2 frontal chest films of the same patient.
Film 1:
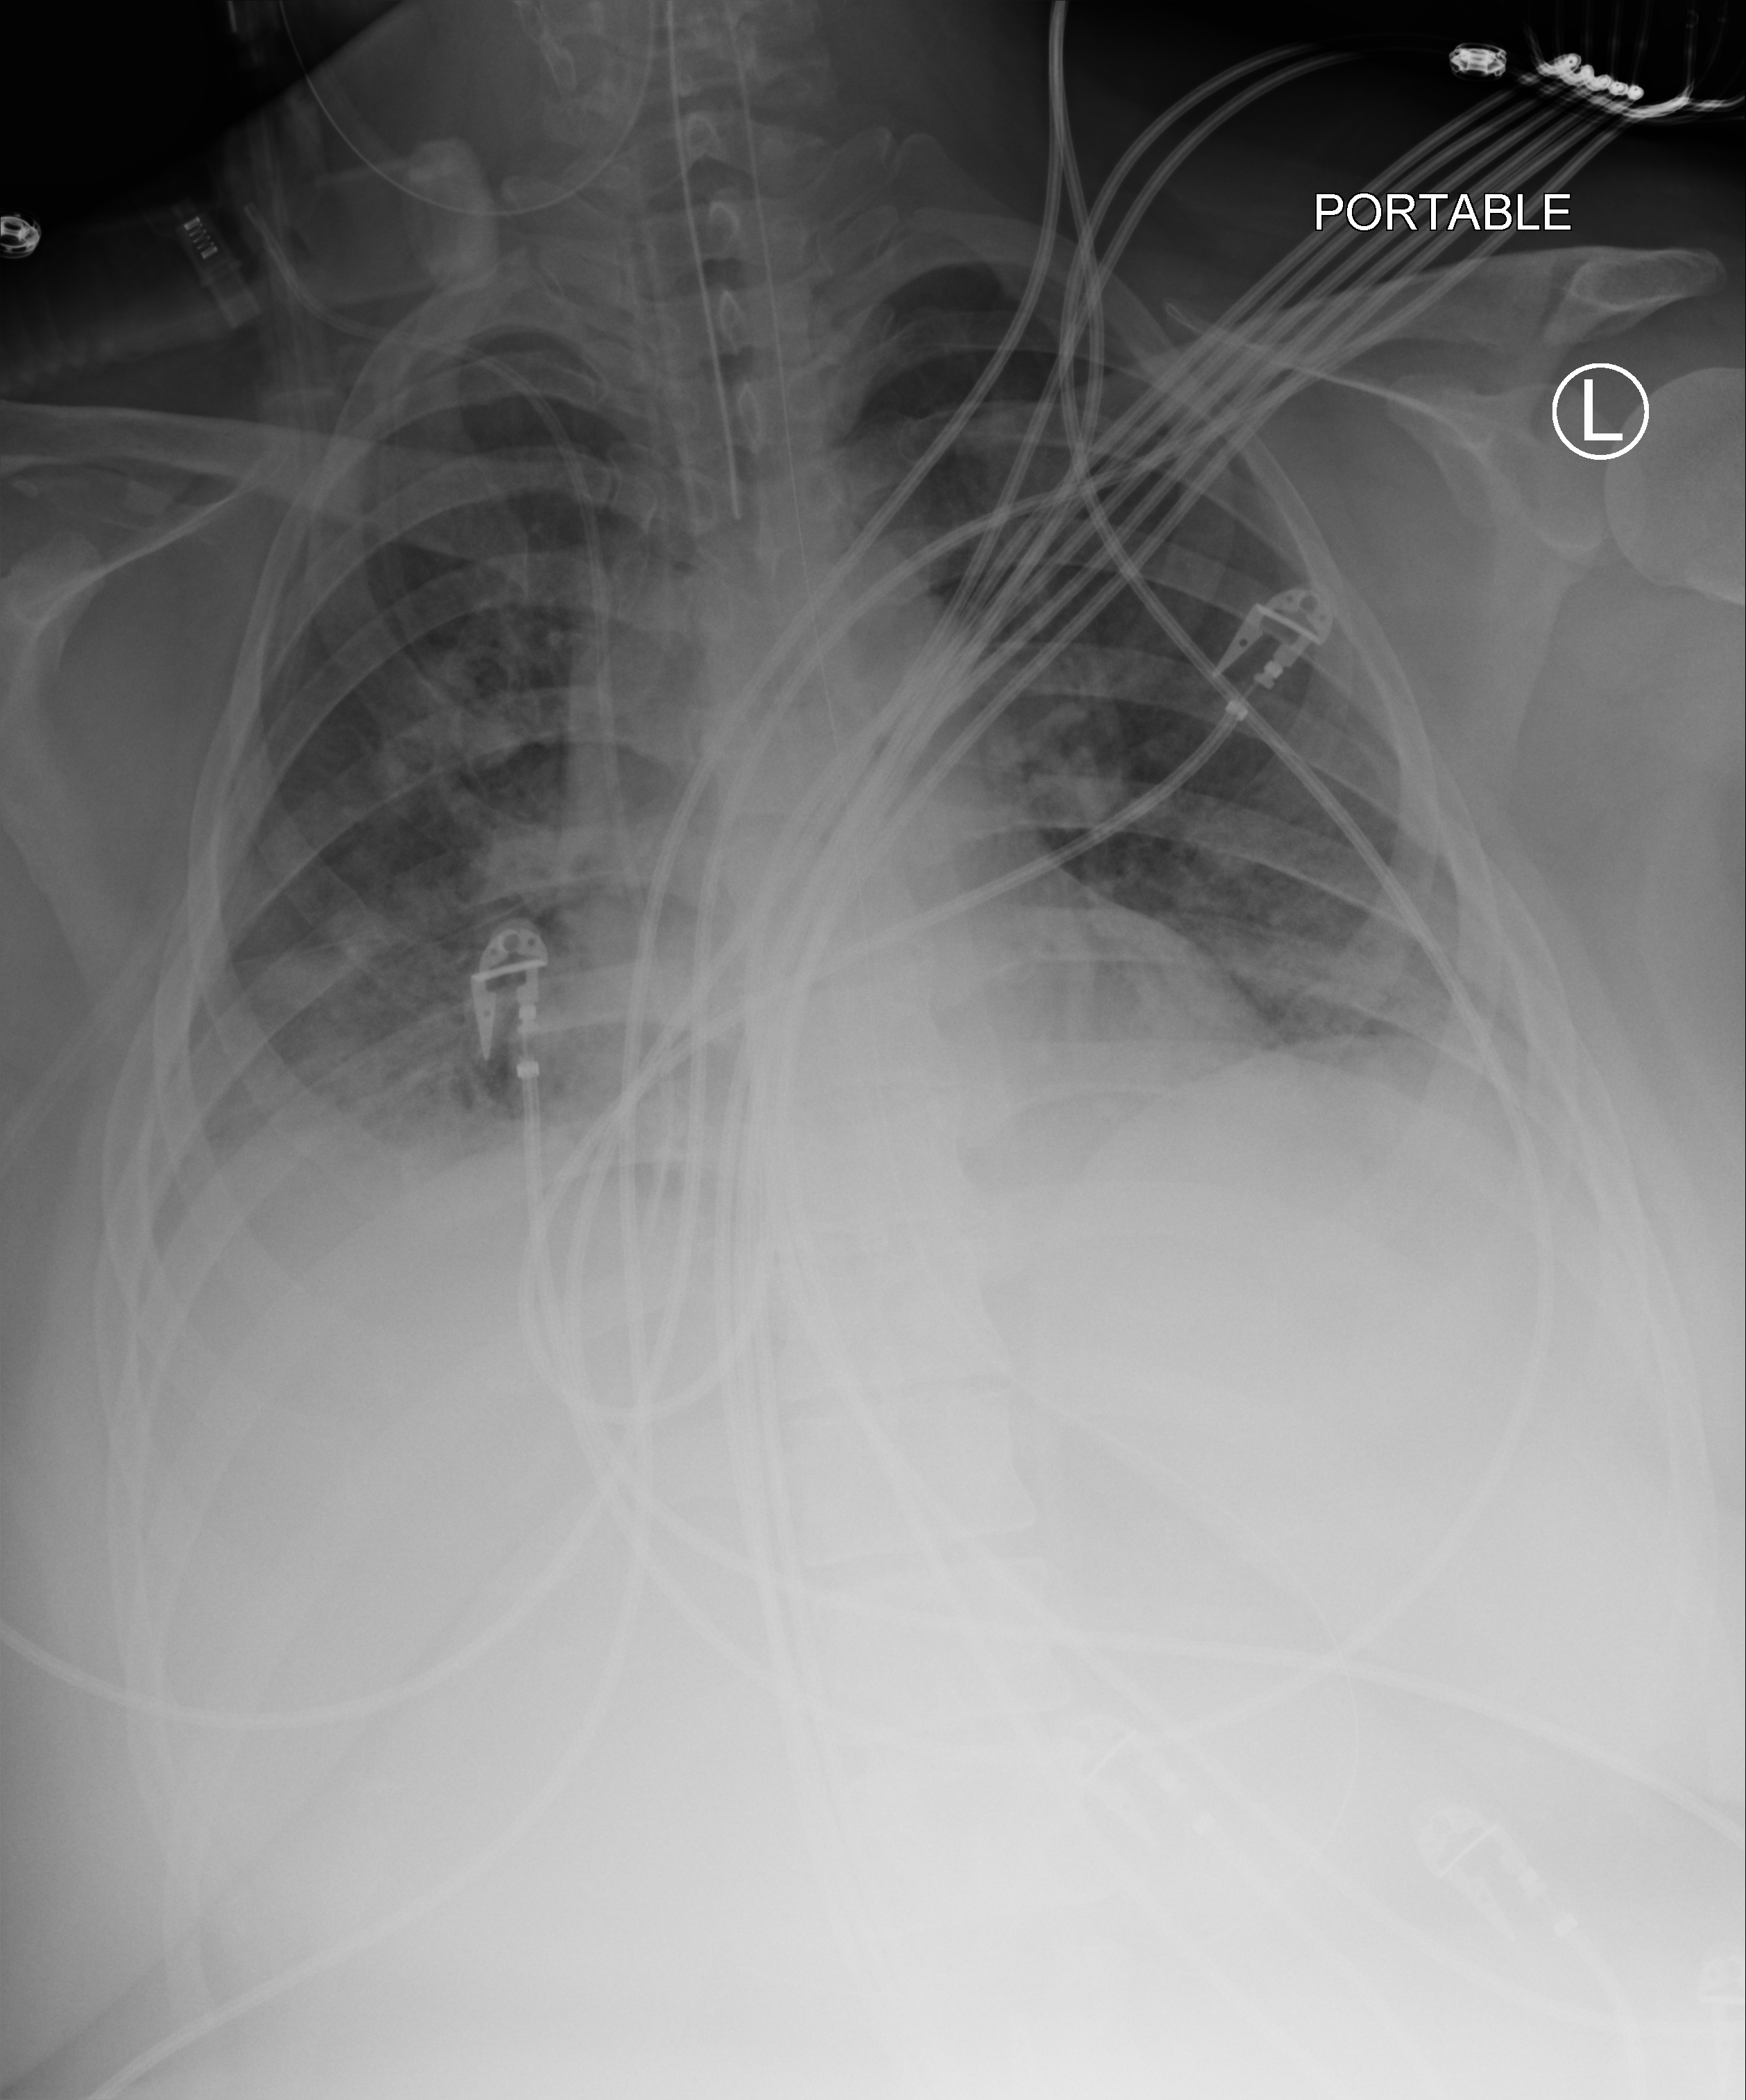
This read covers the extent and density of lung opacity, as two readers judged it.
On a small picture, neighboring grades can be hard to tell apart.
Right lung: mixed opacity, mostly ground-glass, involving 51–75%. Left lung: one reader saw ground-glass opacity, involving 25–50%; the other saw mixed opacity, mostly ground-glass, involving 25–50%.
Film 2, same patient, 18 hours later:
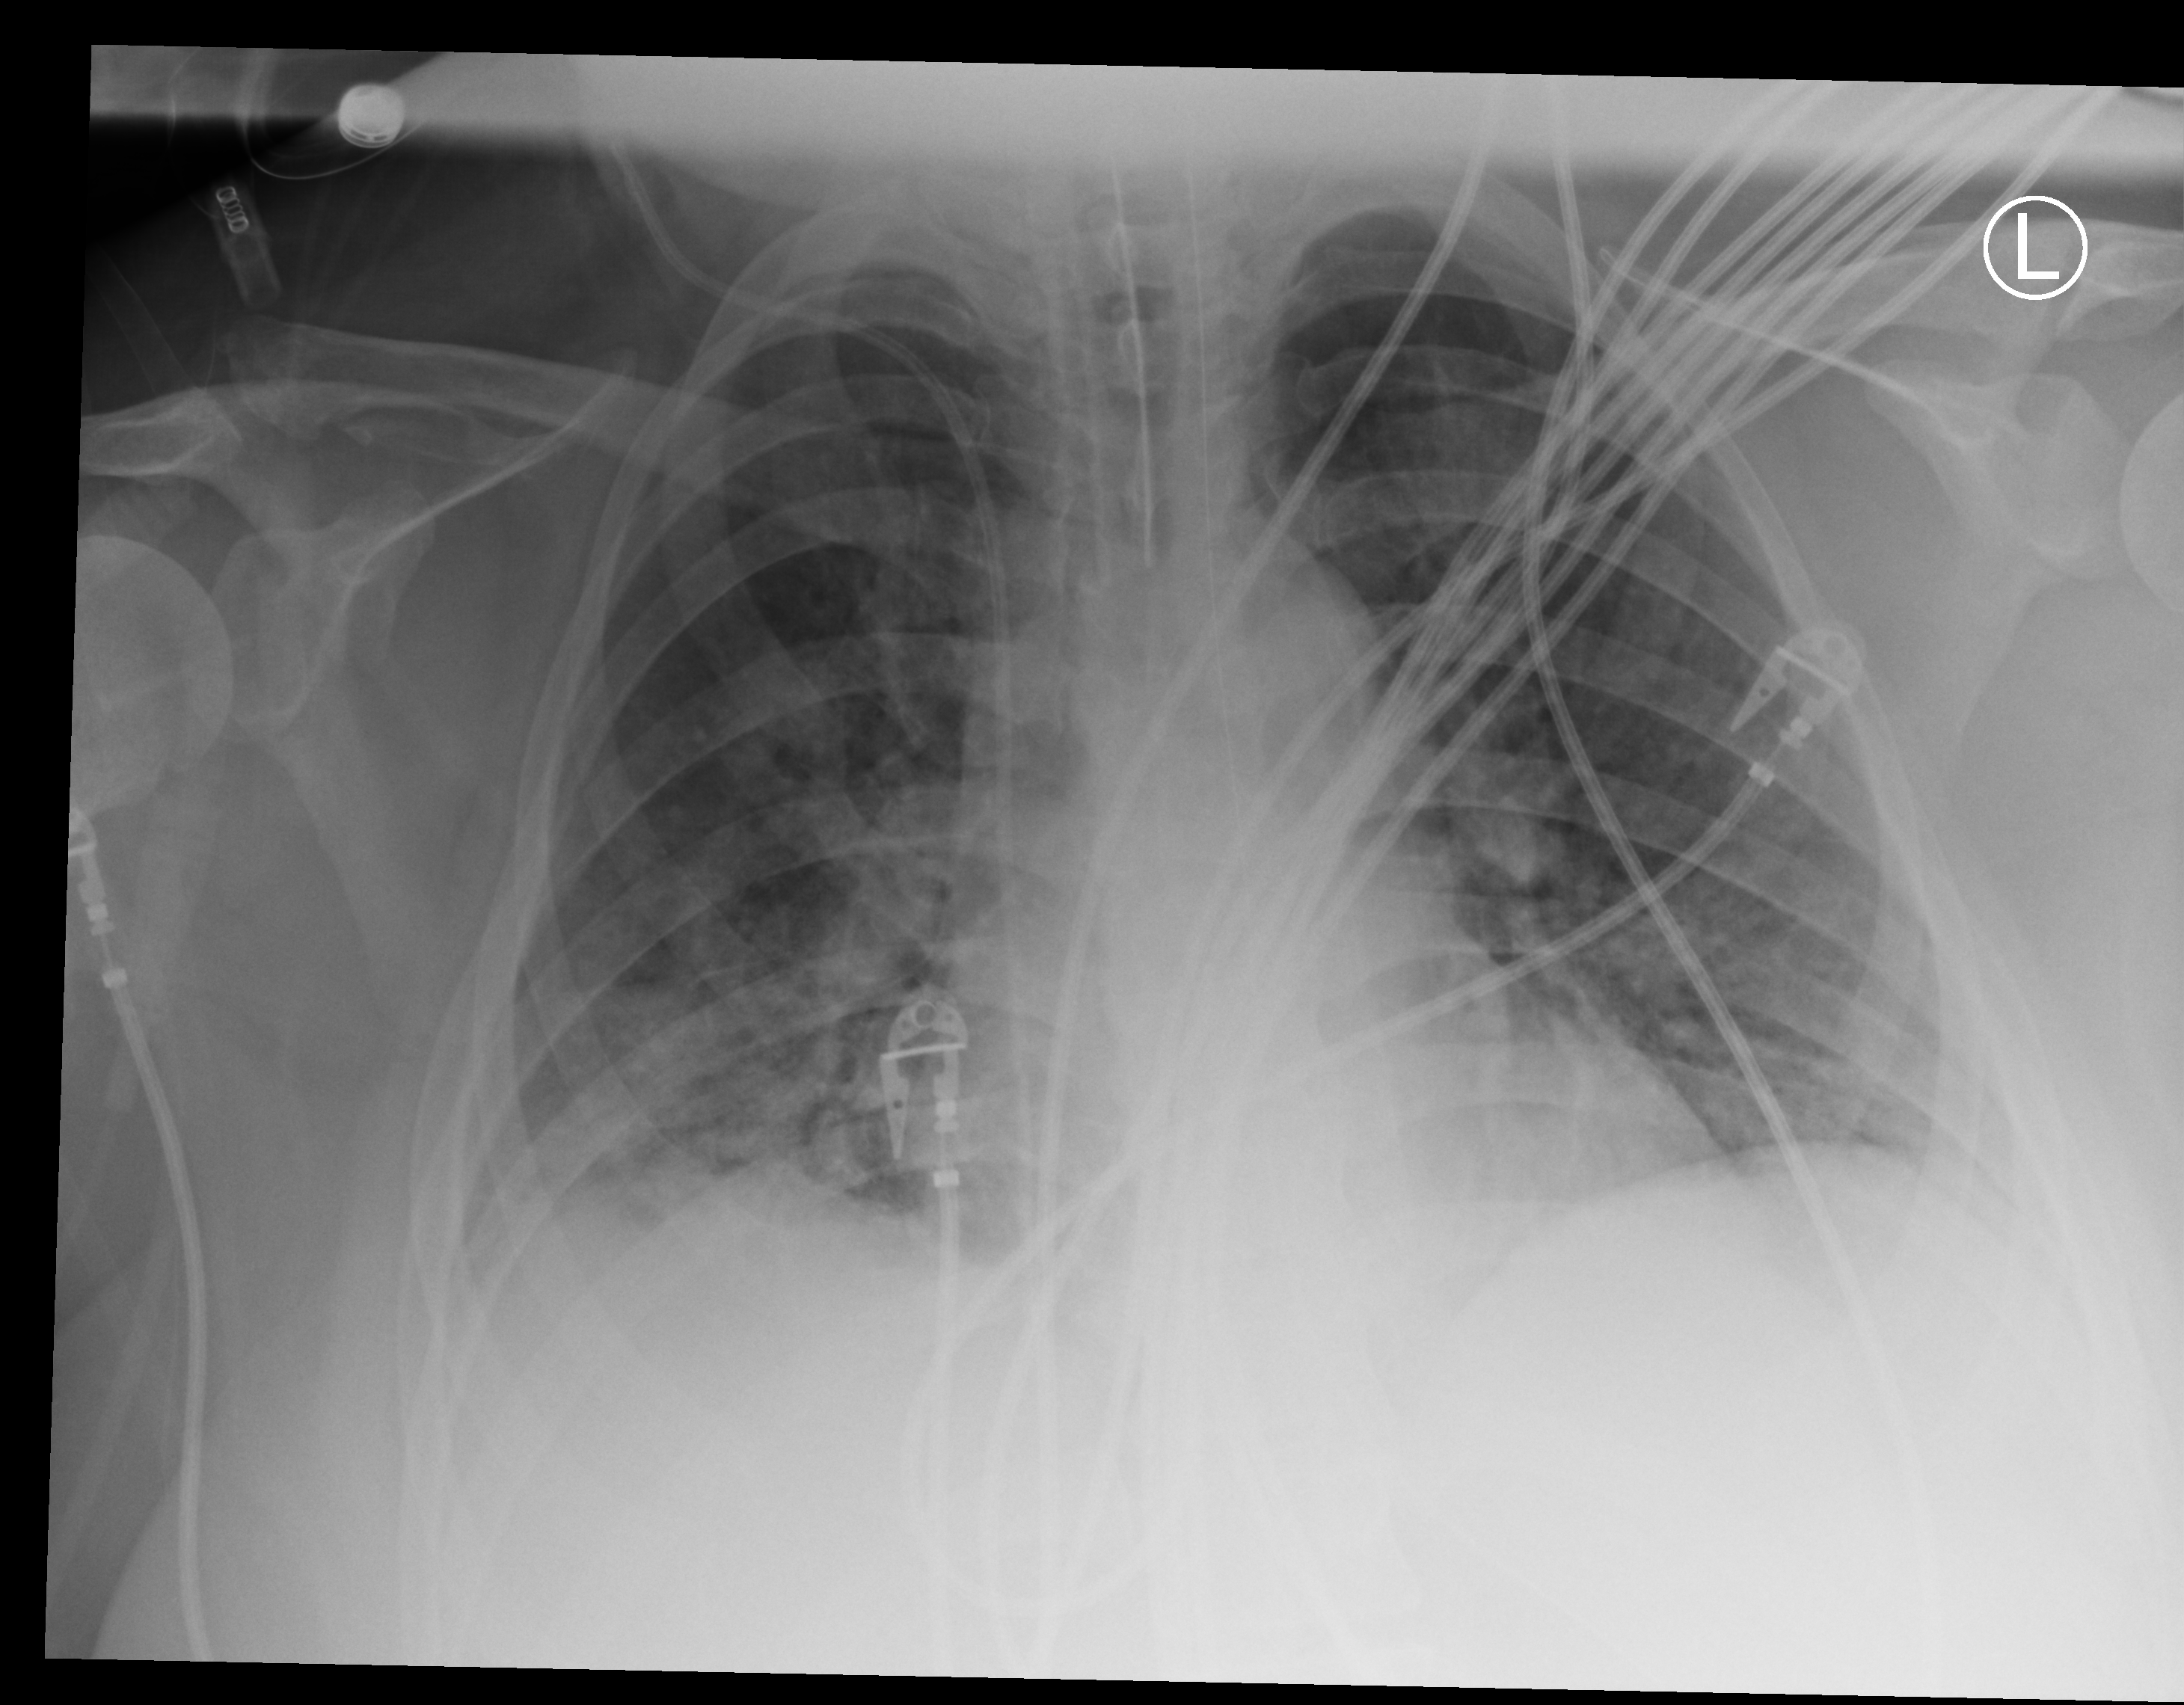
Right lung: mixed opacity, mostly ground-glass, involving 51–75%. Left lung: one reader saw mixed opacity, mostly ground-glass, involving over 75%; the other saw ground-glass opacity, involving 51–75%.
Mean total extent rose from 5 of 8 on the first film to 6.5 on the last.